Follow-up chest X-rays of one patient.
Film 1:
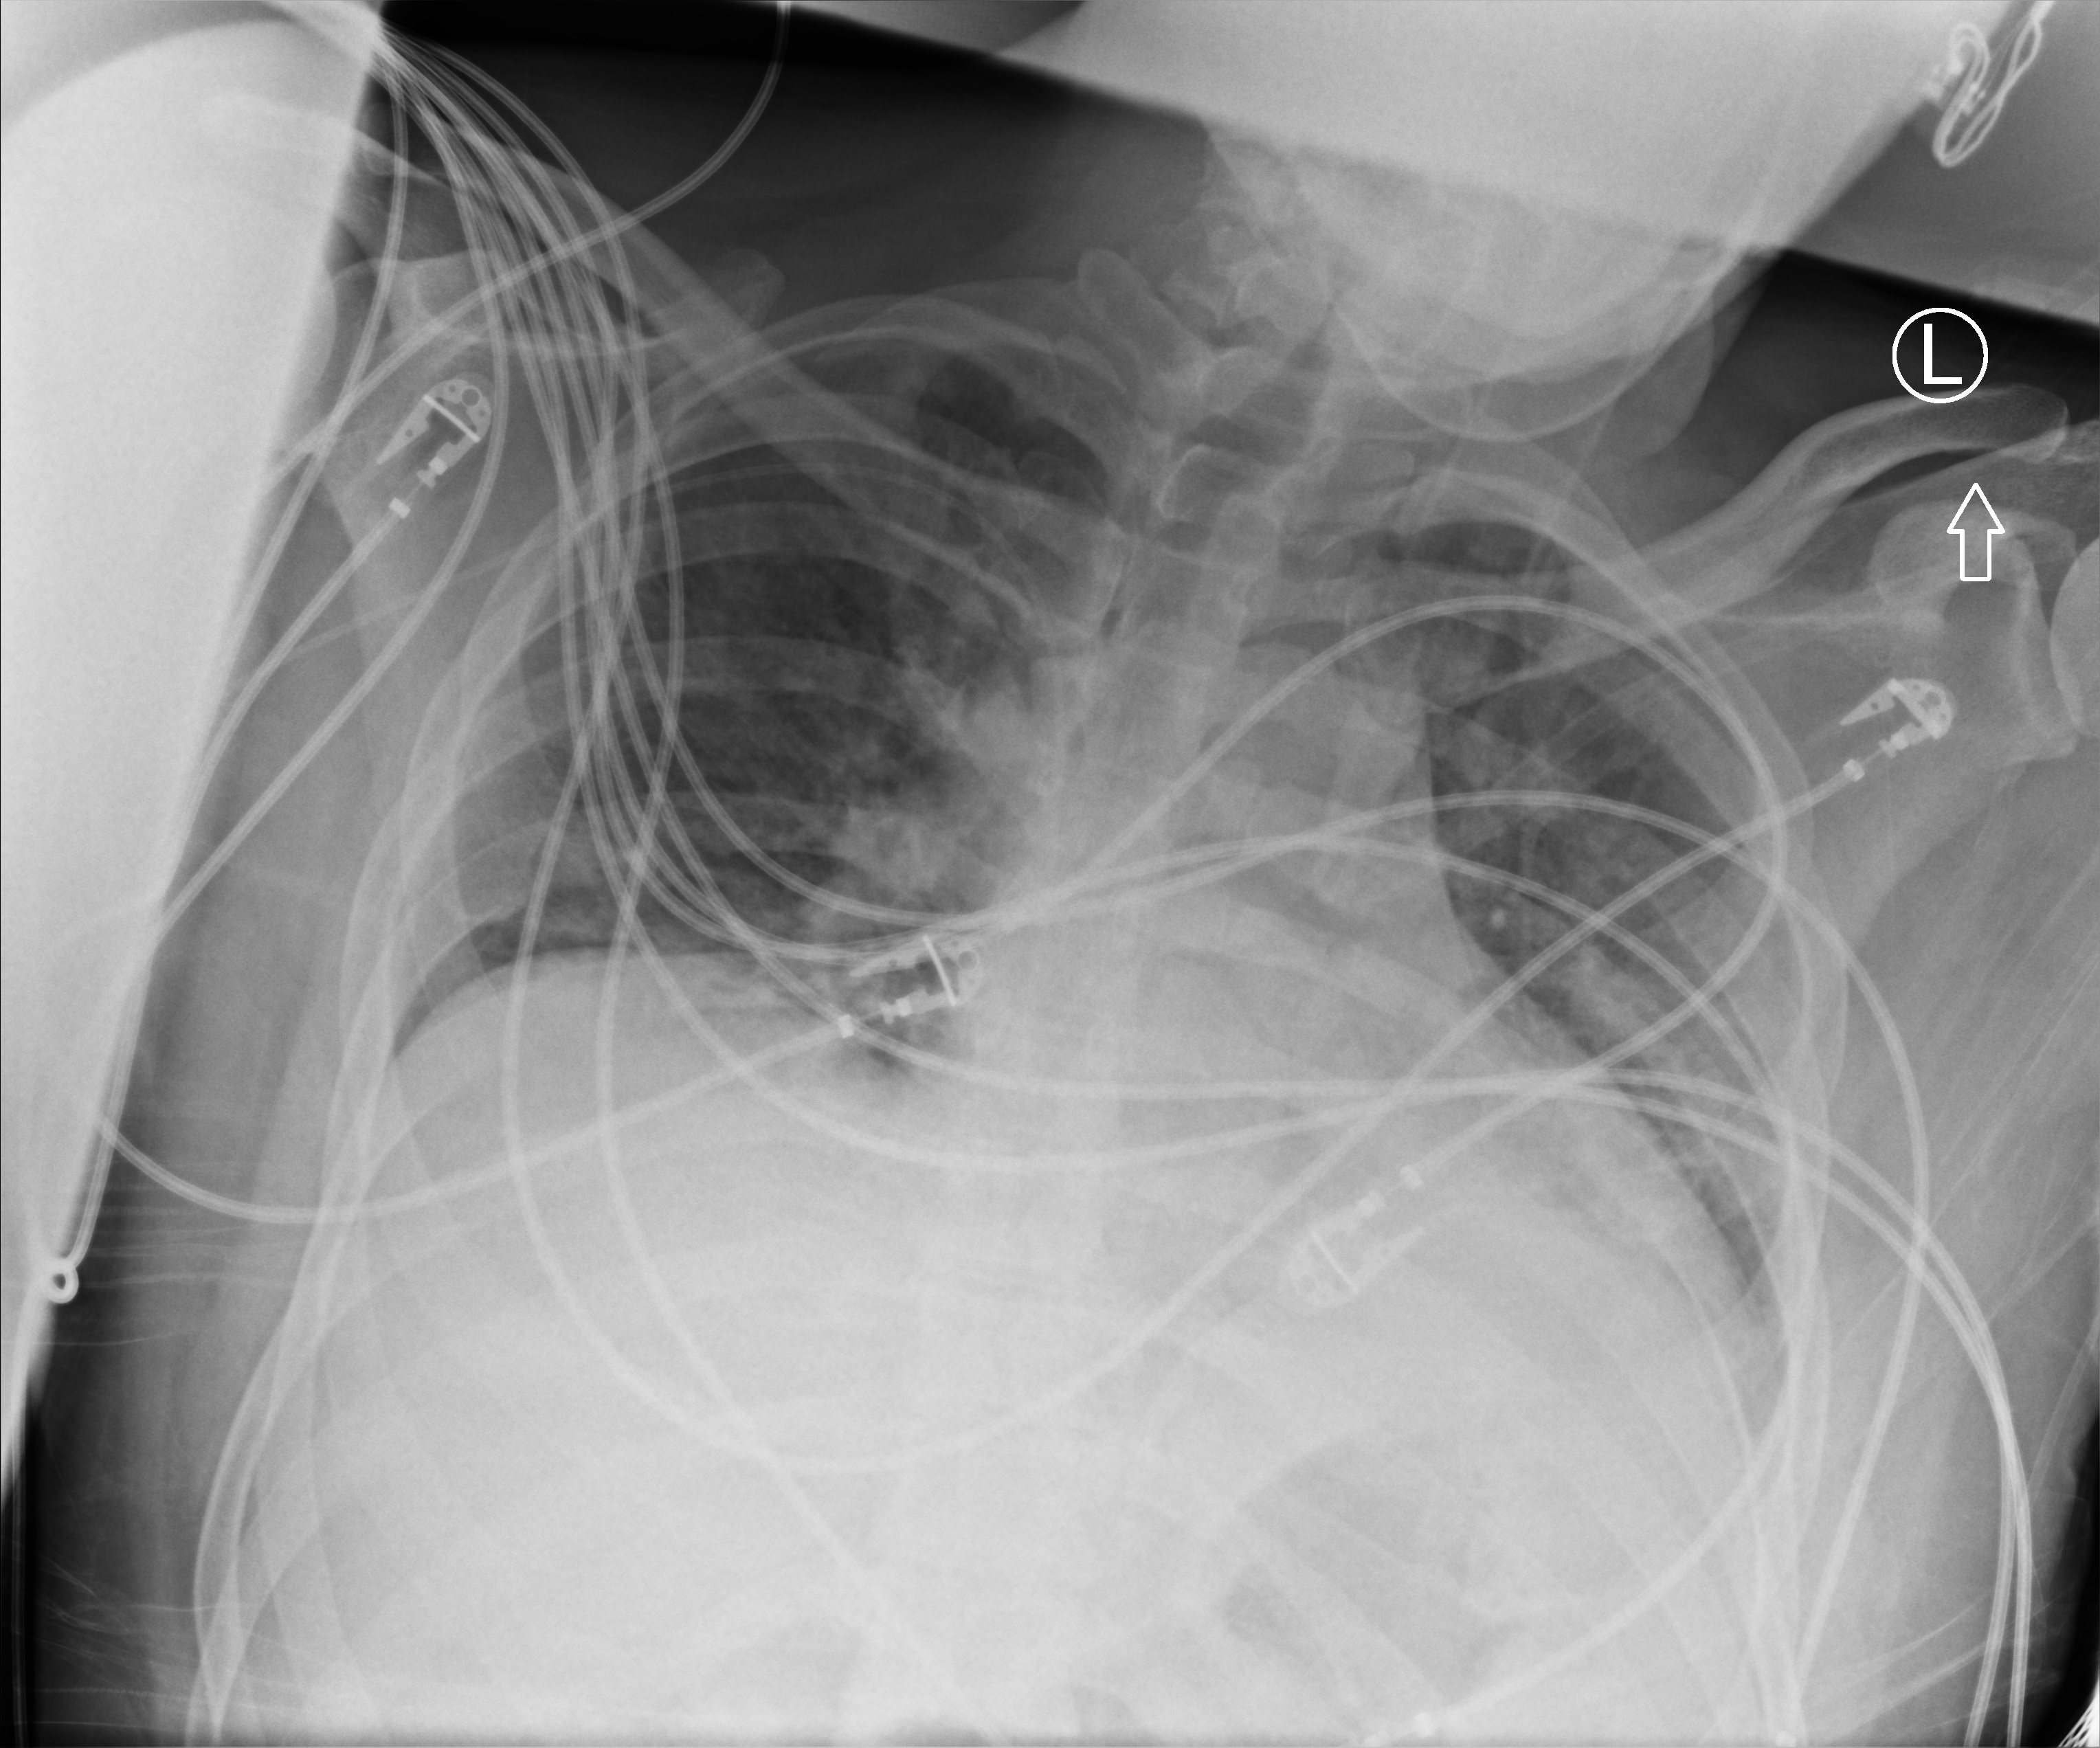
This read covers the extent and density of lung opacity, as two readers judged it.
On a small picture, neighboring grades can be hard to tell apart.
Right lung: clear to one reader; ground-glass opacity involving under 25% to the other. Left lung: one reader saw ground-glass opacity, involving 25–50%; the other saw mixed opacity, mostly ground-glass, involving 25–50%.
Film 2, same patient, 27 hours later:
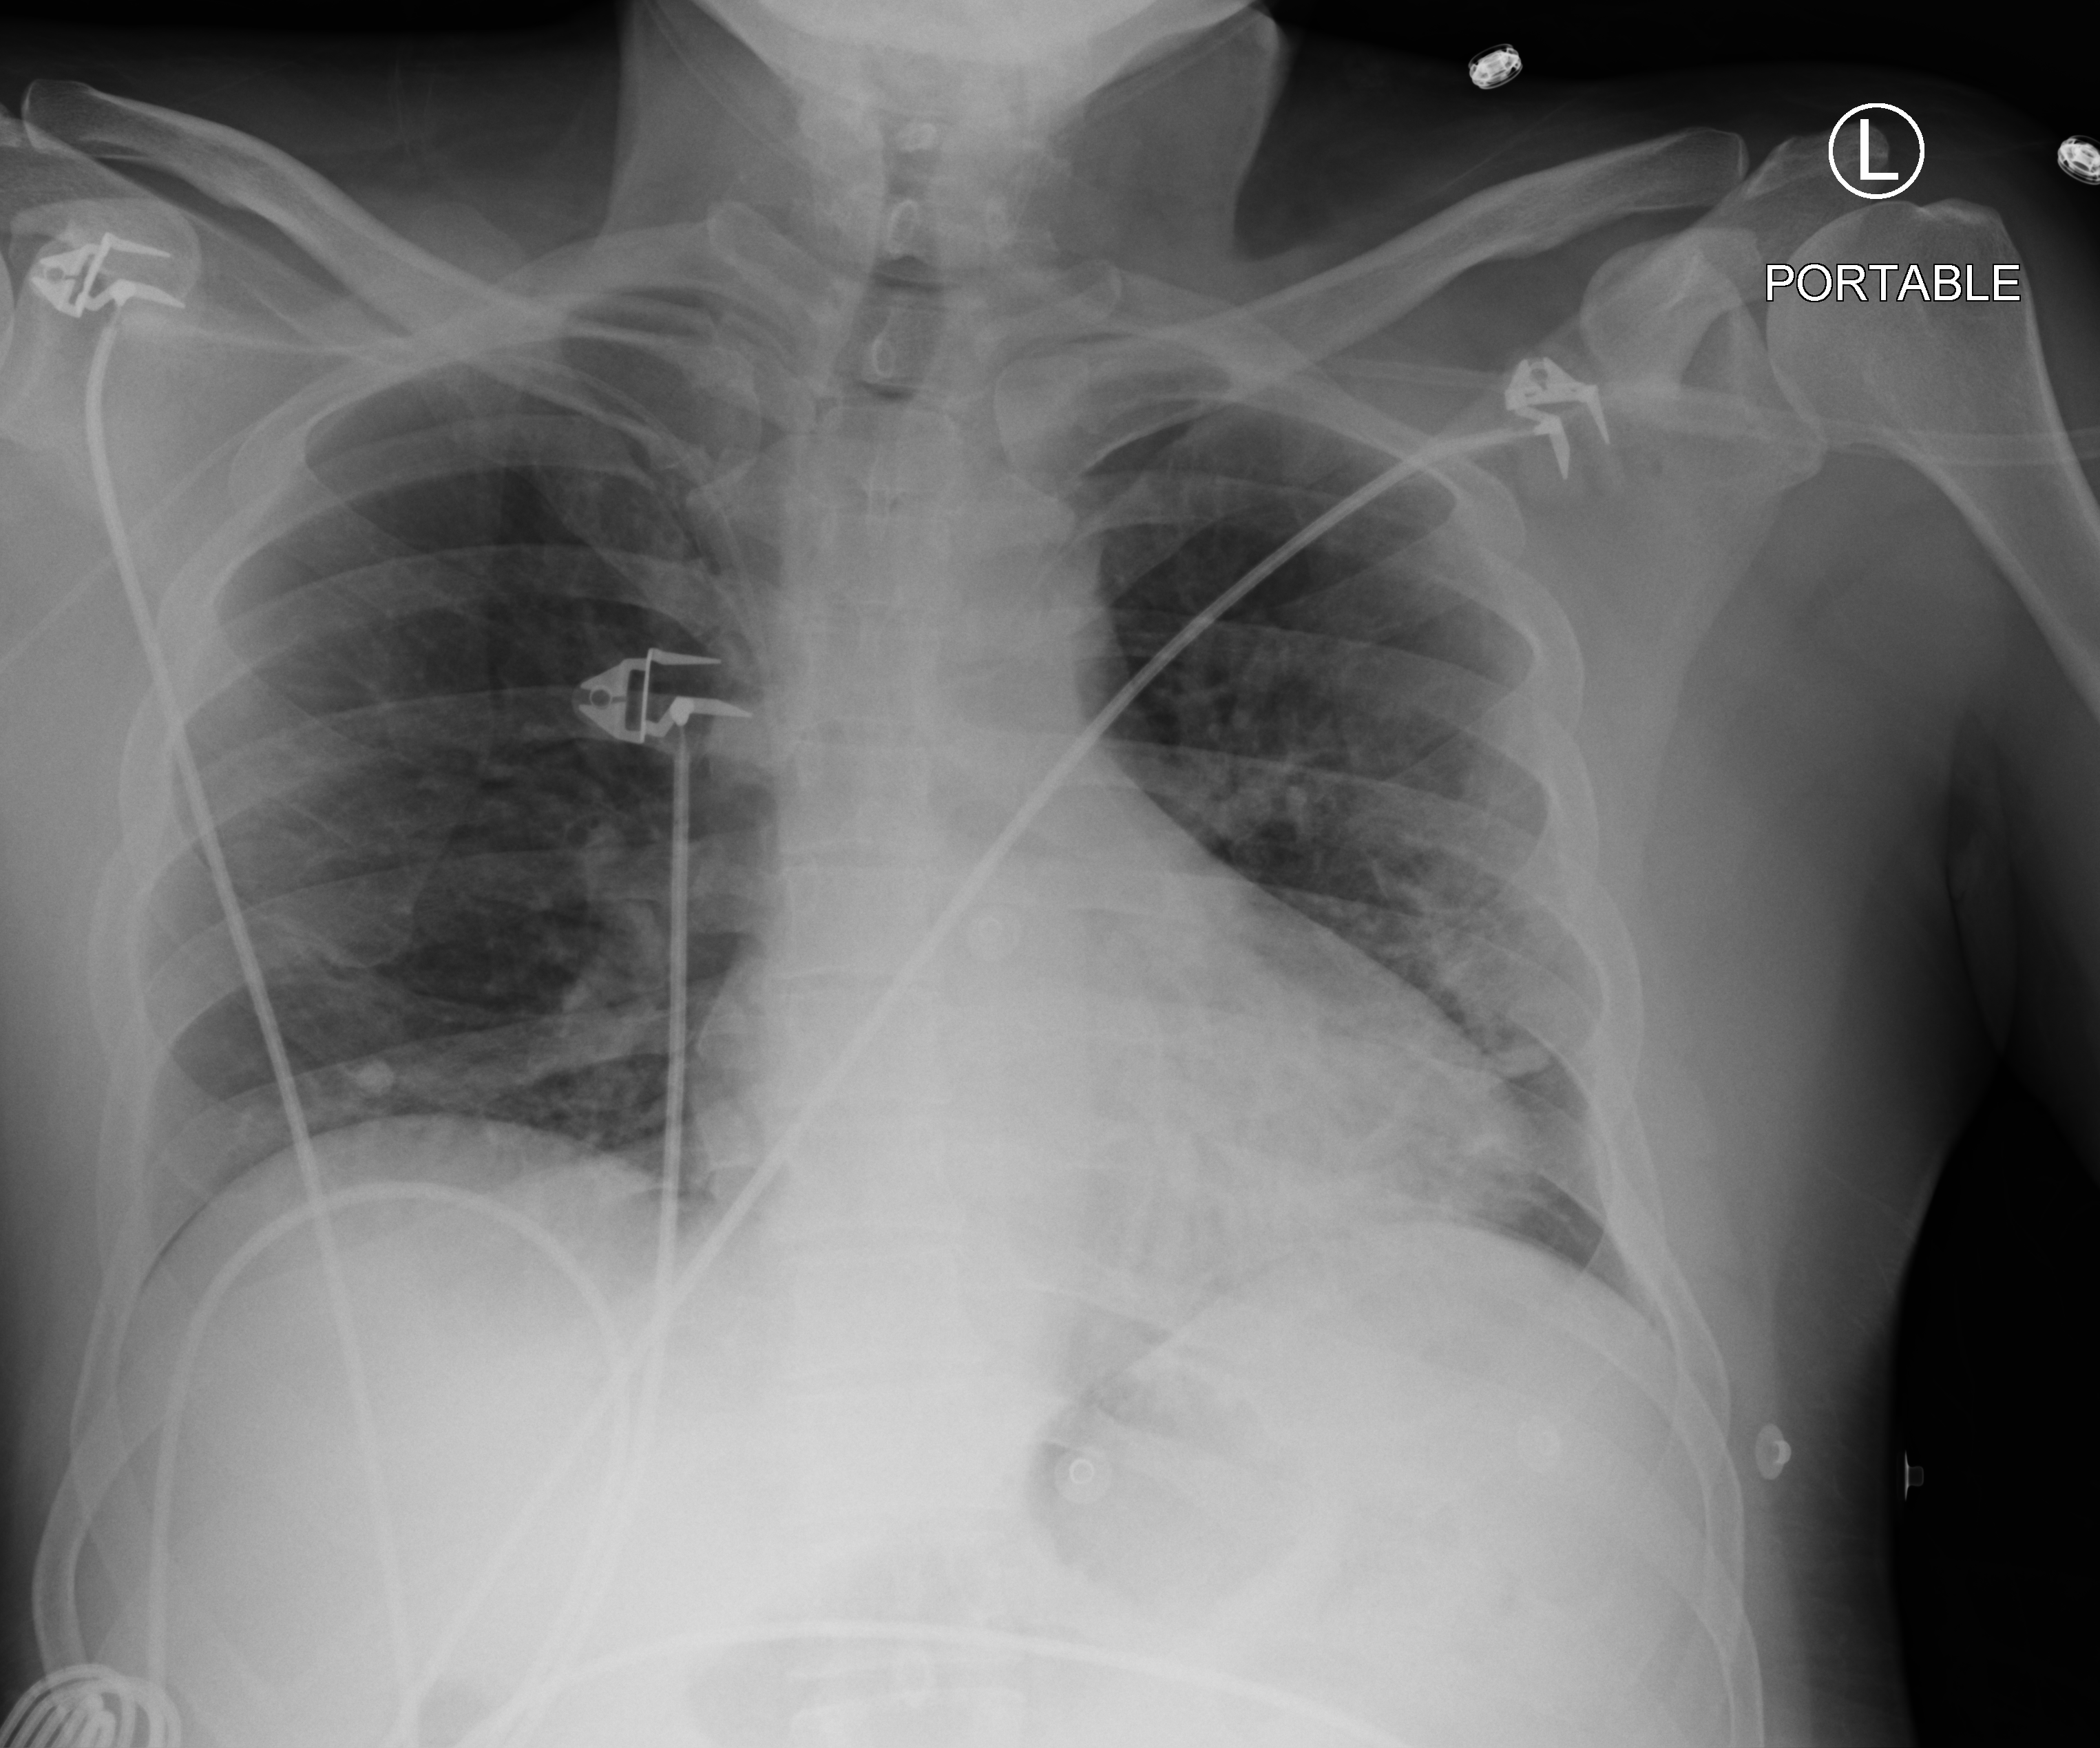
Right lung: clear. Left lung: one reader saw ground-glass opacity, involving under 25%; the other saw mixed opacity, mostly ground-glass, involving 25–50%.
From the first film to the last, mean total extent fell from 2.5 to 1.5 of 8.